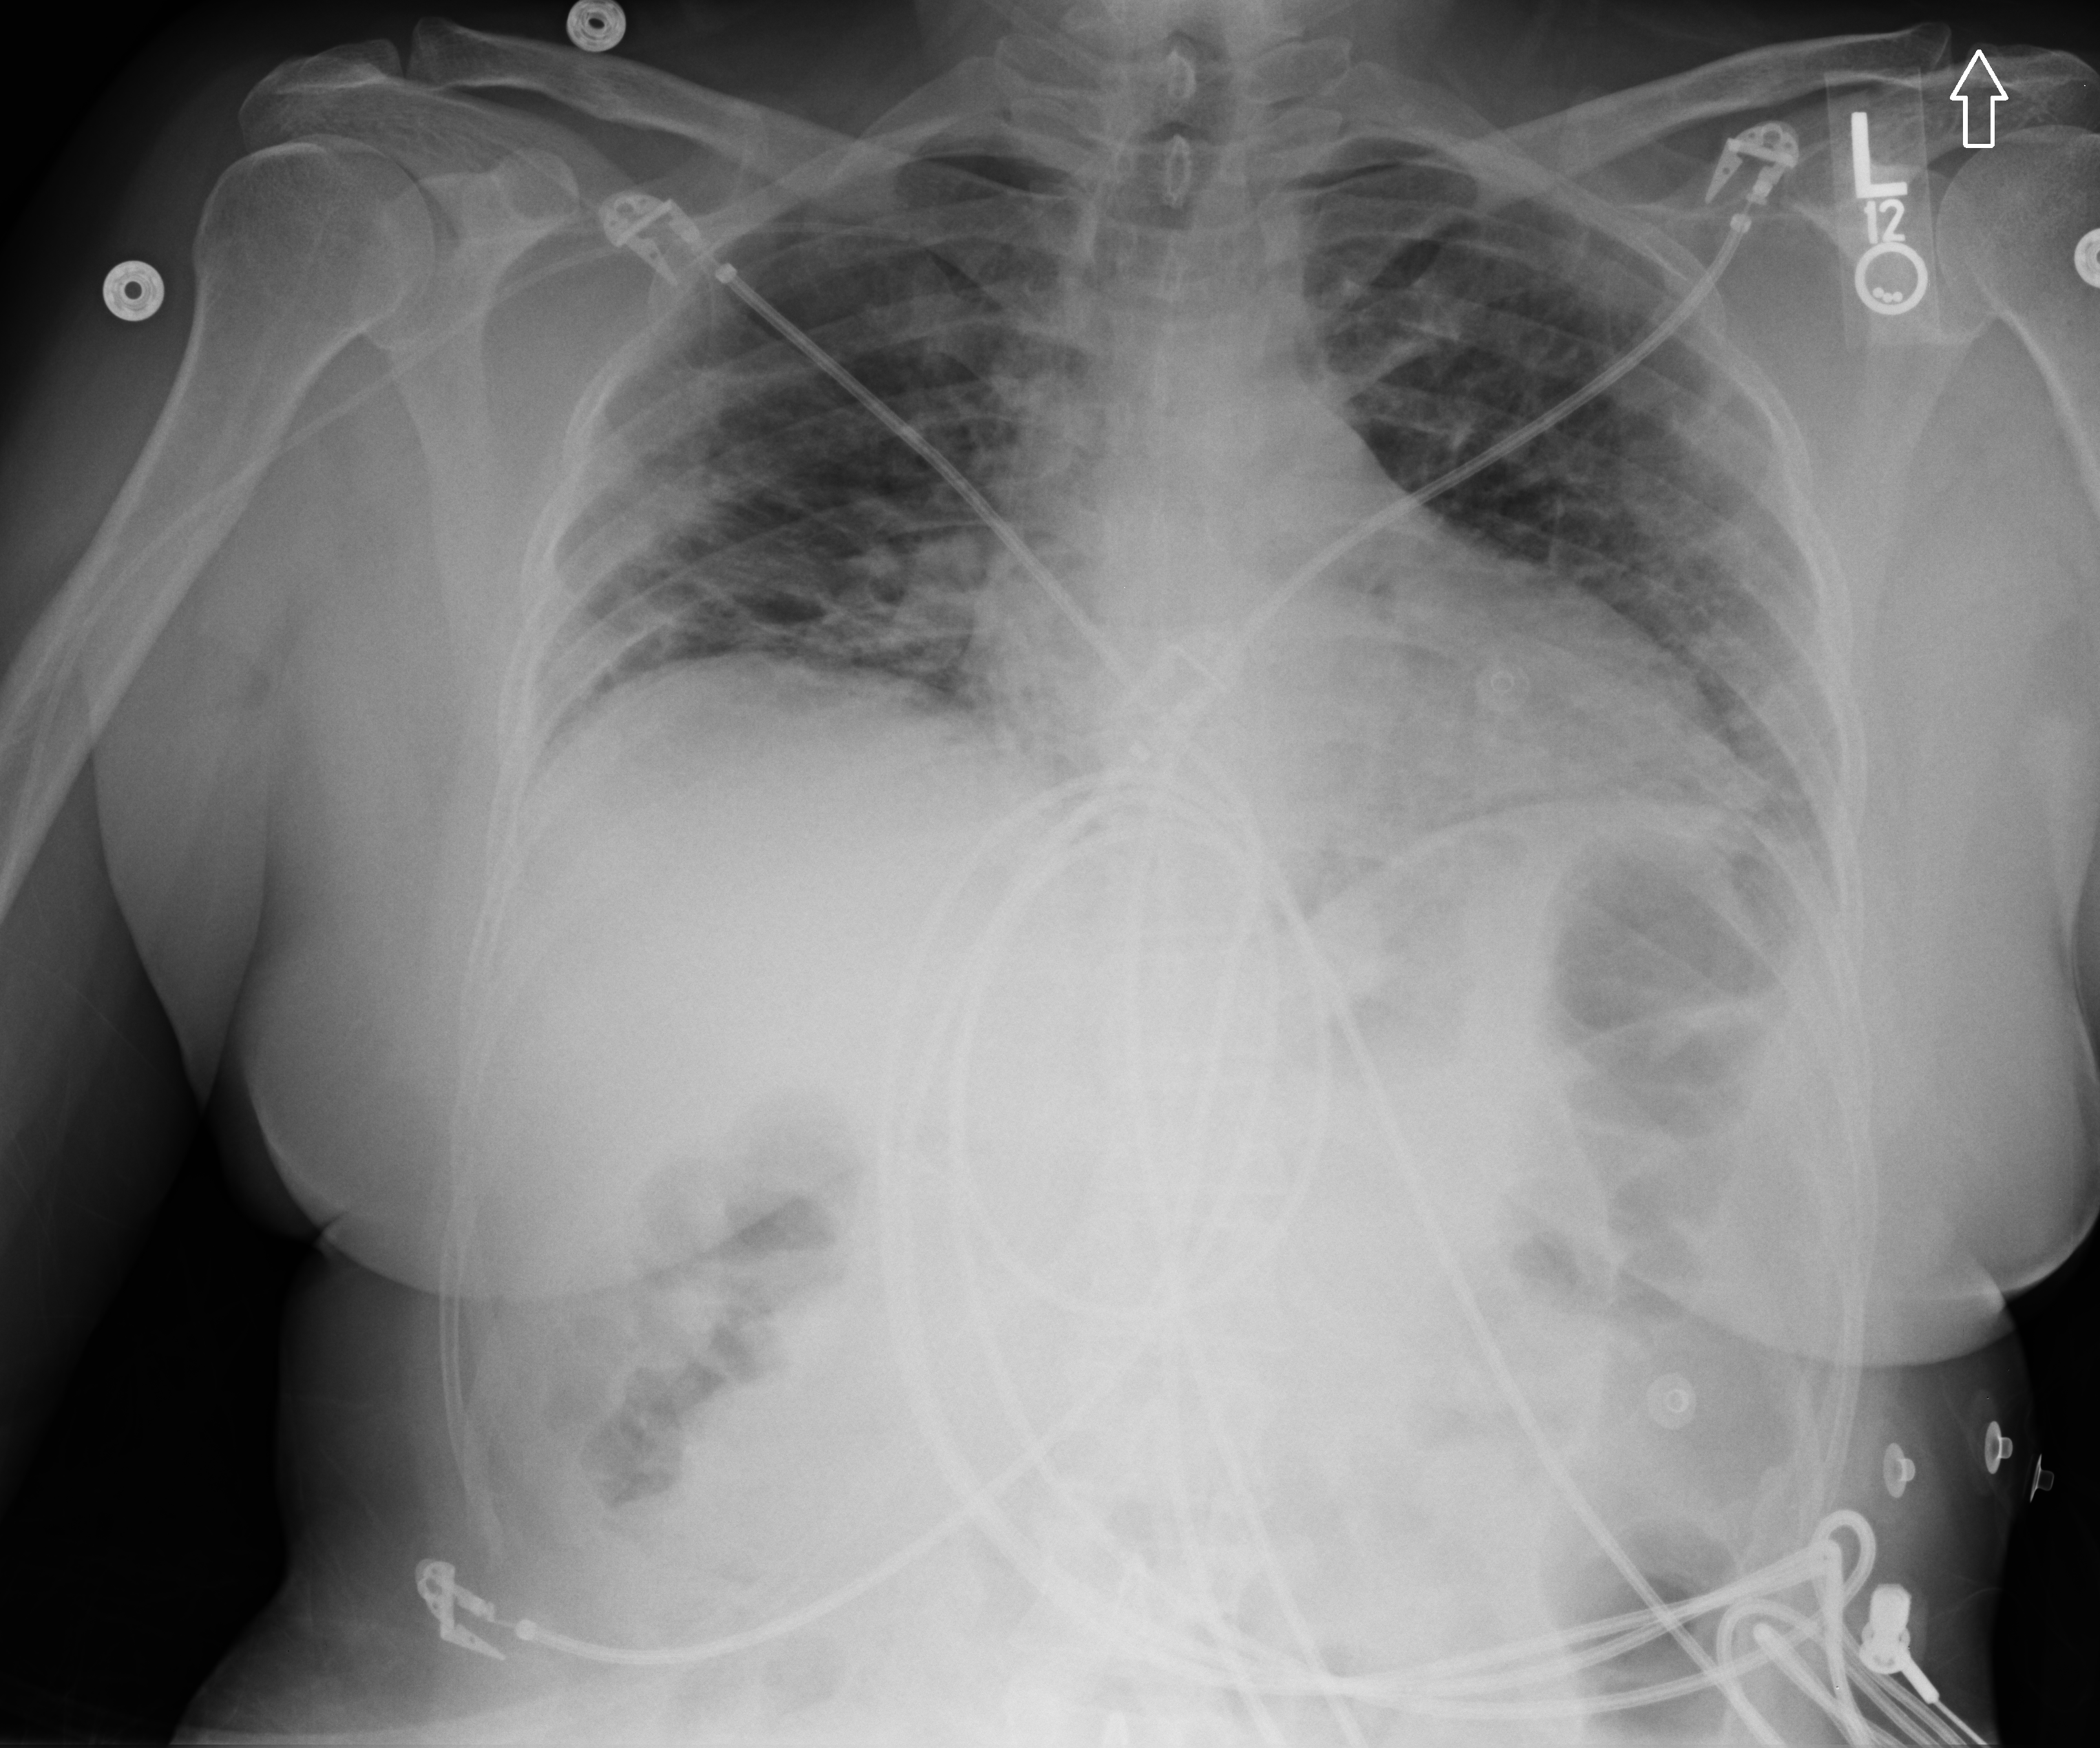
Frontal chest film.
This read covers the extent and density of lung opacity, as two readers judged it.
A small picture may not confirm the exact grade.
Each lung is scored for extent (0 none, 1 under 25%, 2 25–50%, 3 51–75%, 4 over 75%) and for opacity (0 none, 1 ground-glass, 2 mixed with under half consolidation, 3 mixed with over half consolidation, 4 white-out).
Reader 1: extent right 3, left 3 (total 6); opacity right 2, left 2 (total 4).
Reader 2: extent right 2, left 2 (total 4); opacity right 3, left 3 (total 6).